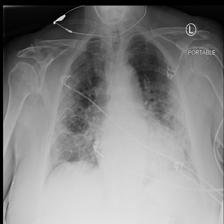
Chest X-ray, frontal view.
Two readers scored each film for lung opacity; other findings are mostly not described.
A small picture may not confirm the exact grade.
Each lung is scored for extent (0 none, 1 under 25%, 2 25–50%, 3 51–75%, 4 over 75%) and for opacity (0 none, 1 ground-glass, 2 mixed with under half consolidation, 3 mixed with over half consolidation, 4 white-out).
Reader 1: extent right 2, left 2 (total 4); opacity right 1, left 2 (total 3).
Reader 2: extent right 2, left 3 (total 5); opacity right 1, left 2 (total 3).